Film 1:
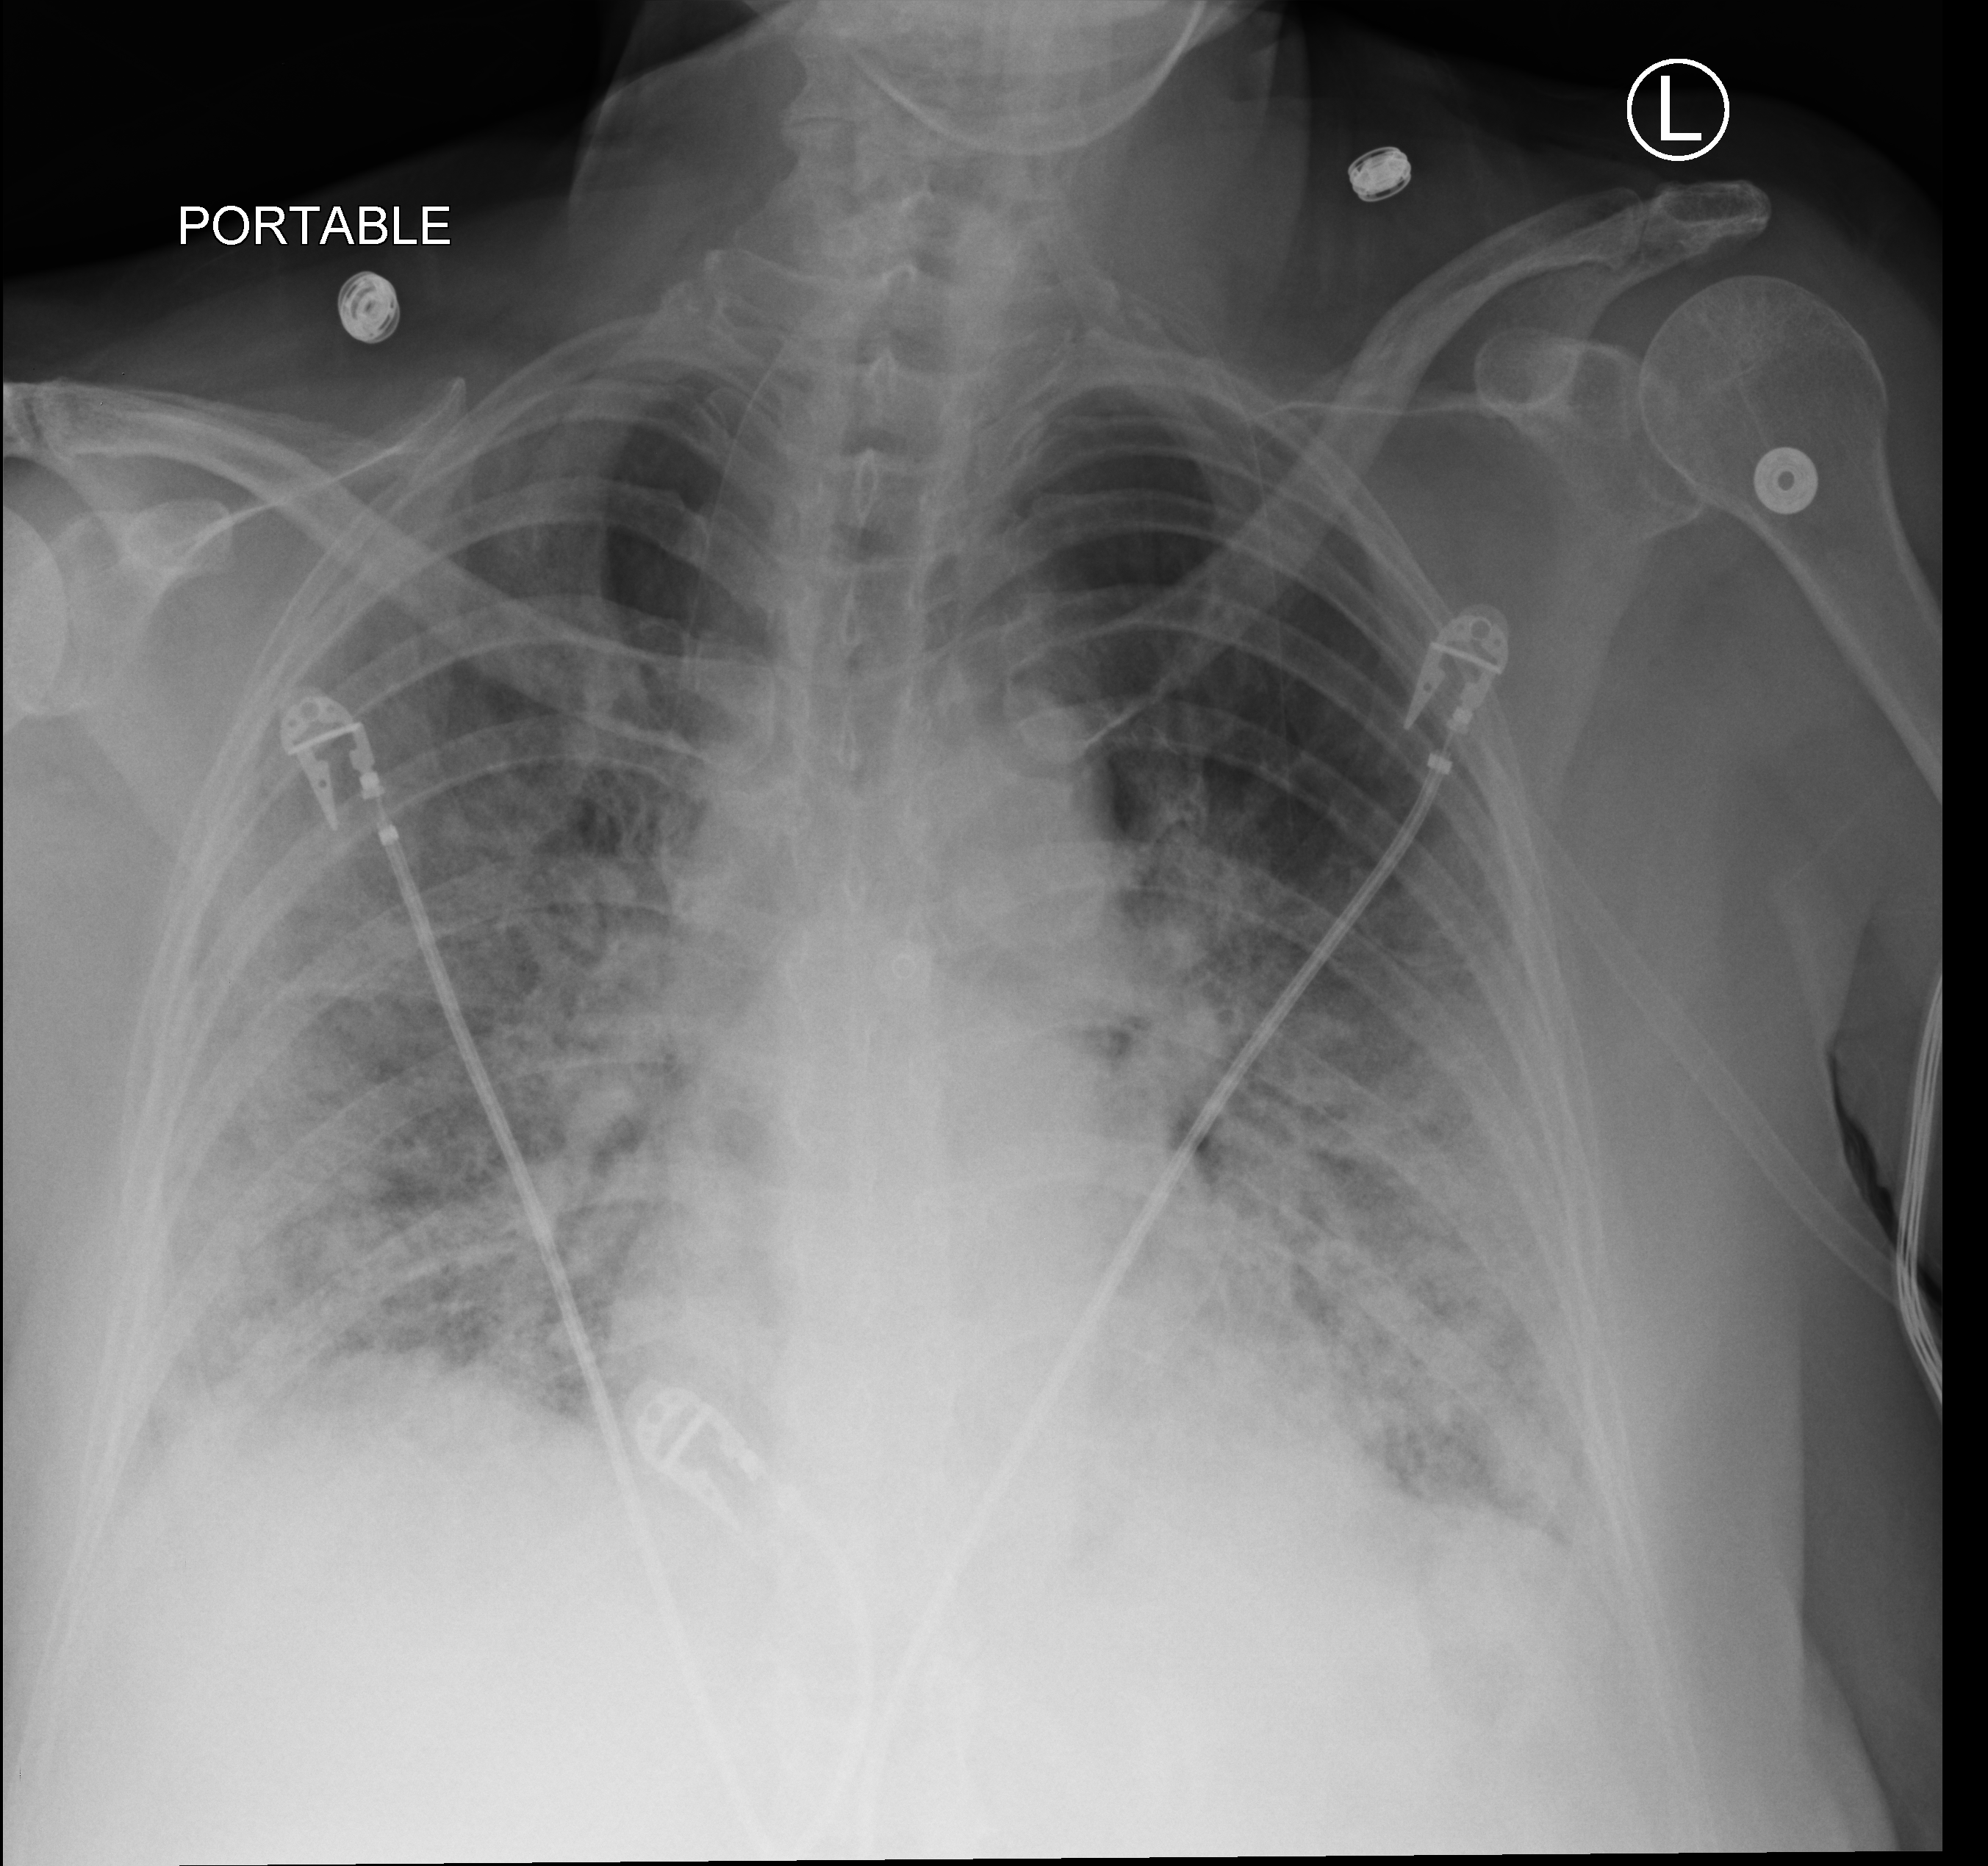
Frontal chest film.
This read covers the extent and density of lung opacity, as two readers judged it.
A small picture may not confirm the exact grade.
Right lung: one reader saw ground-glass opacity, involving 51–75%; the other saw mixed opacity, mostly ground-glass, involving over 75%. Left lung: one reader saw mixed opacity, mostly ground-glass, involving 25–50%; the other saw mixed opacity, mostly consolidation, involving 51–75%.
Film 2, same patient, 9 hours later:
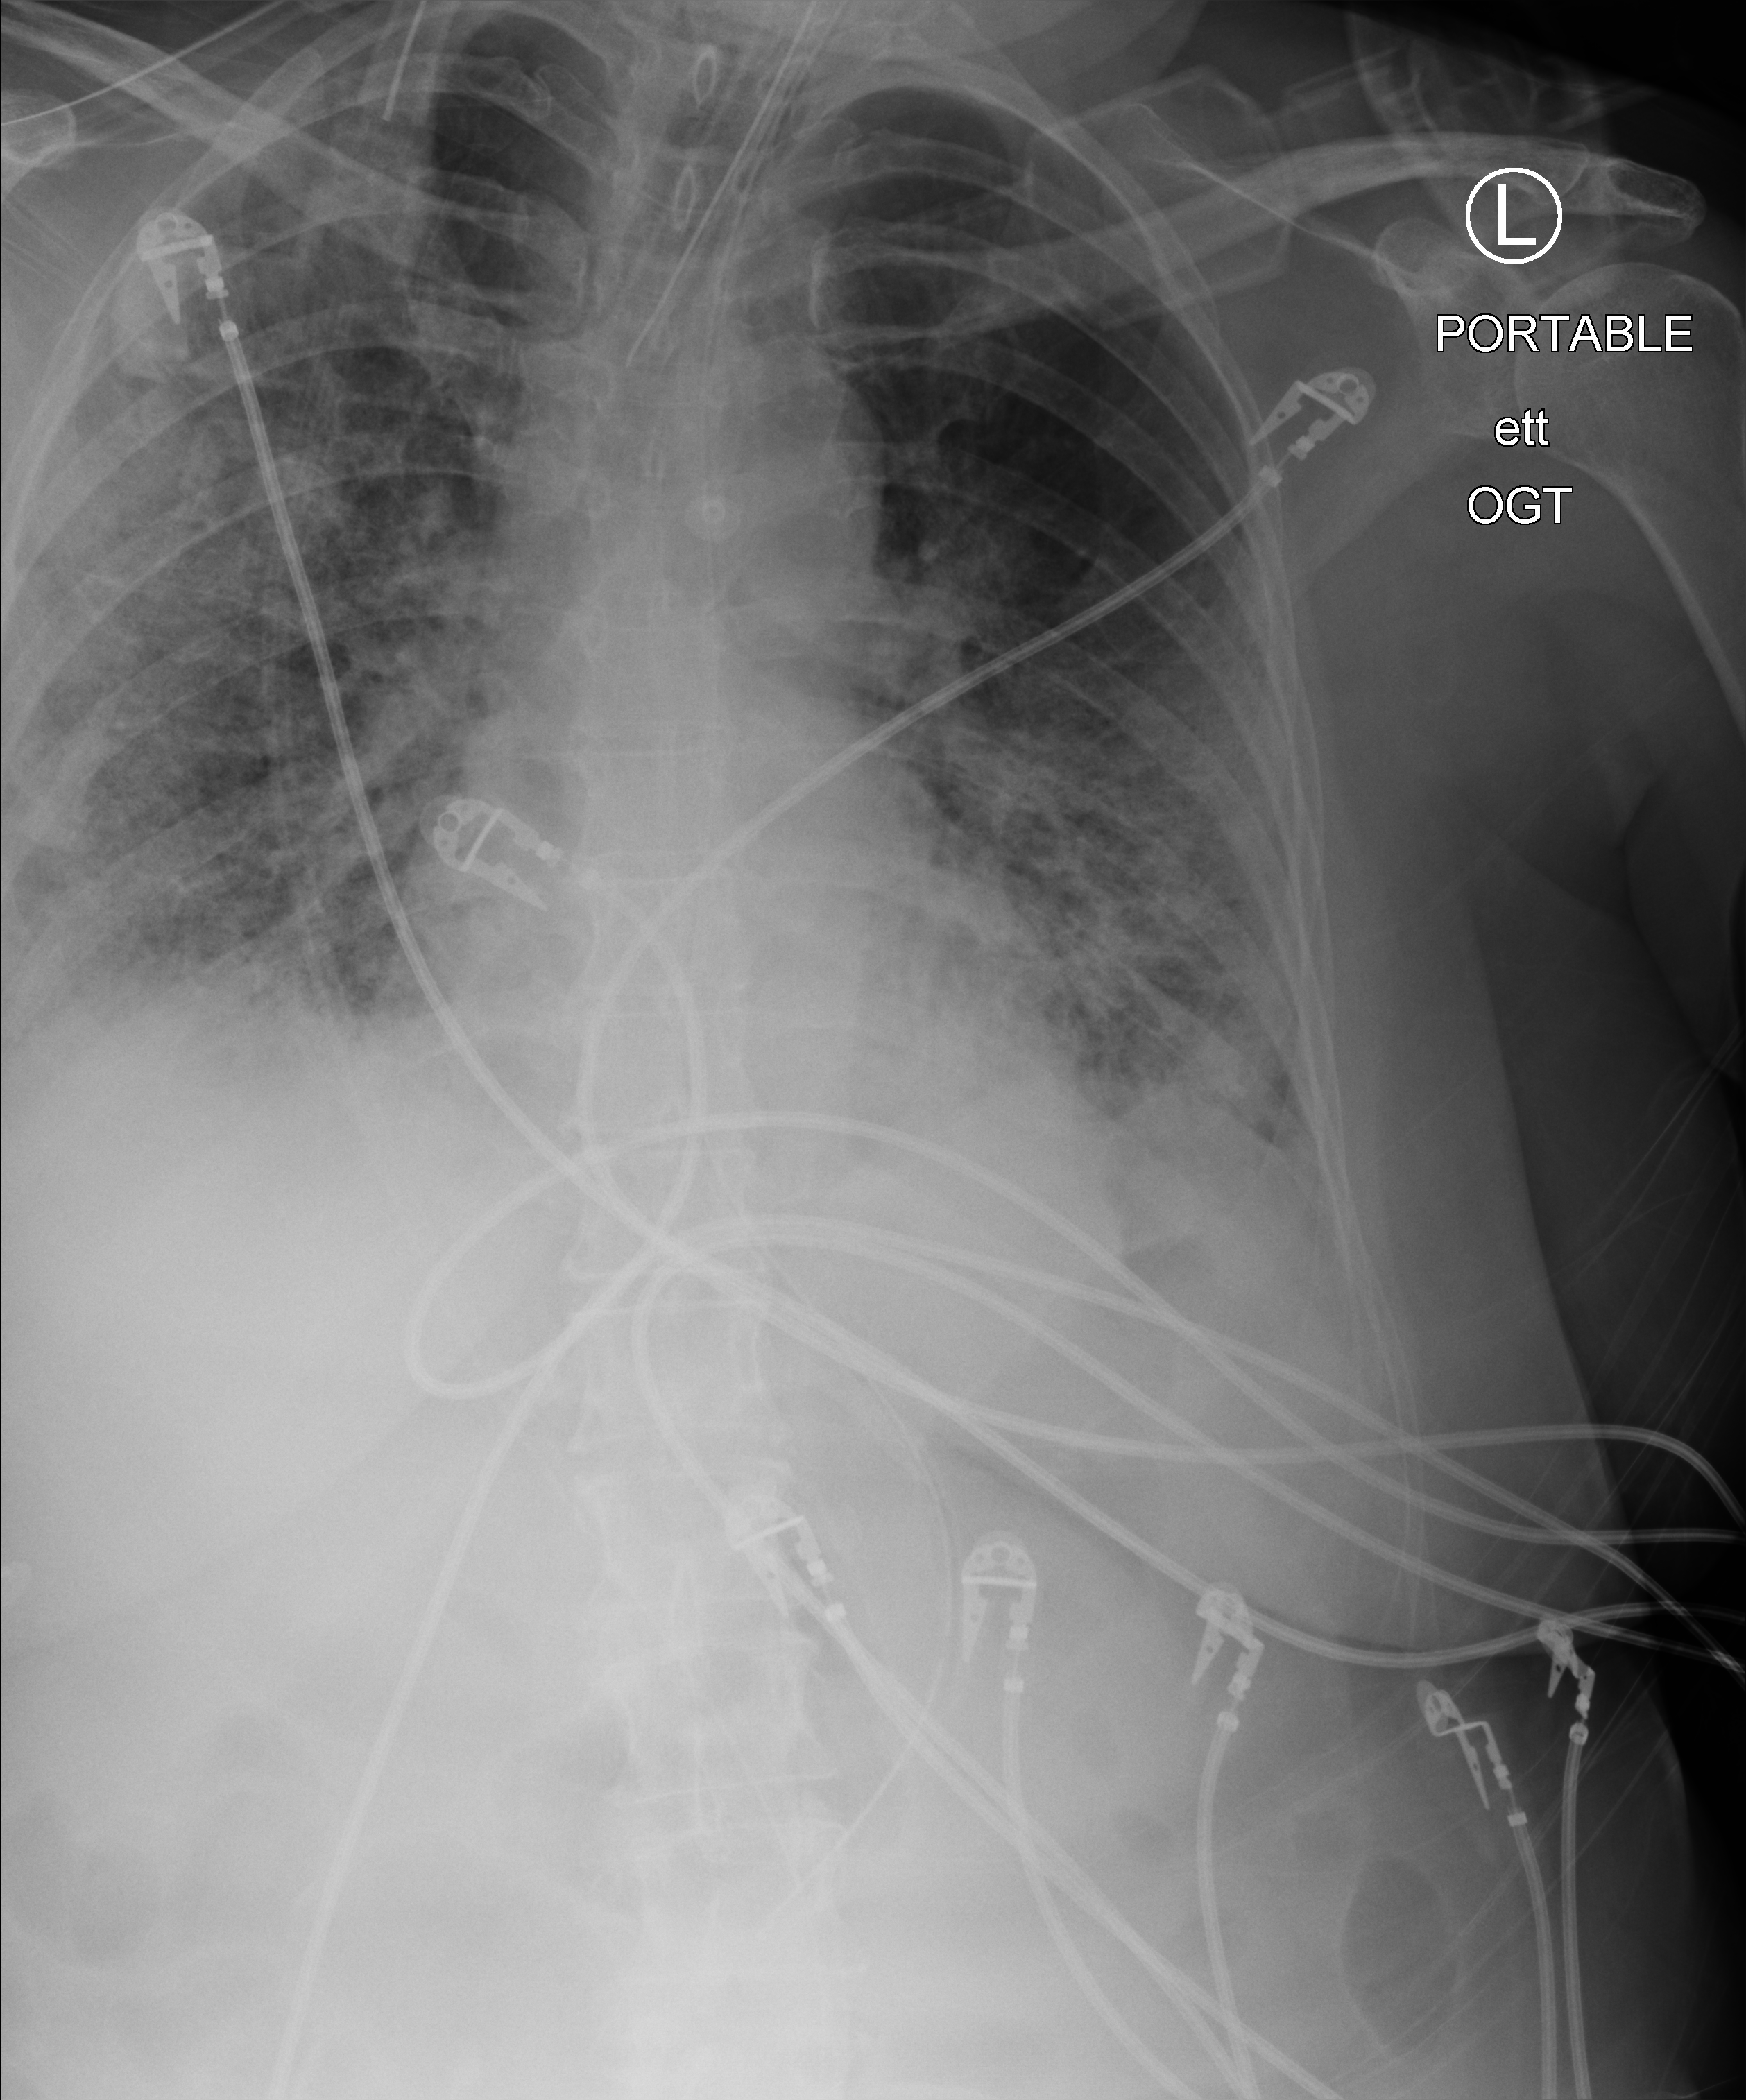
Right lung: one reader saw ground-glass opacity, involving 51–75%; the other saw mixed opacity, mostly ground-glass, involving over 75%. Left lung: one reader saw ground-glass opacity, involving 25–50%; the other saw mixed opacity, mostly ground-glass, involving 51–75%.
The first and last films have the same mean total extent, 6 of 8.